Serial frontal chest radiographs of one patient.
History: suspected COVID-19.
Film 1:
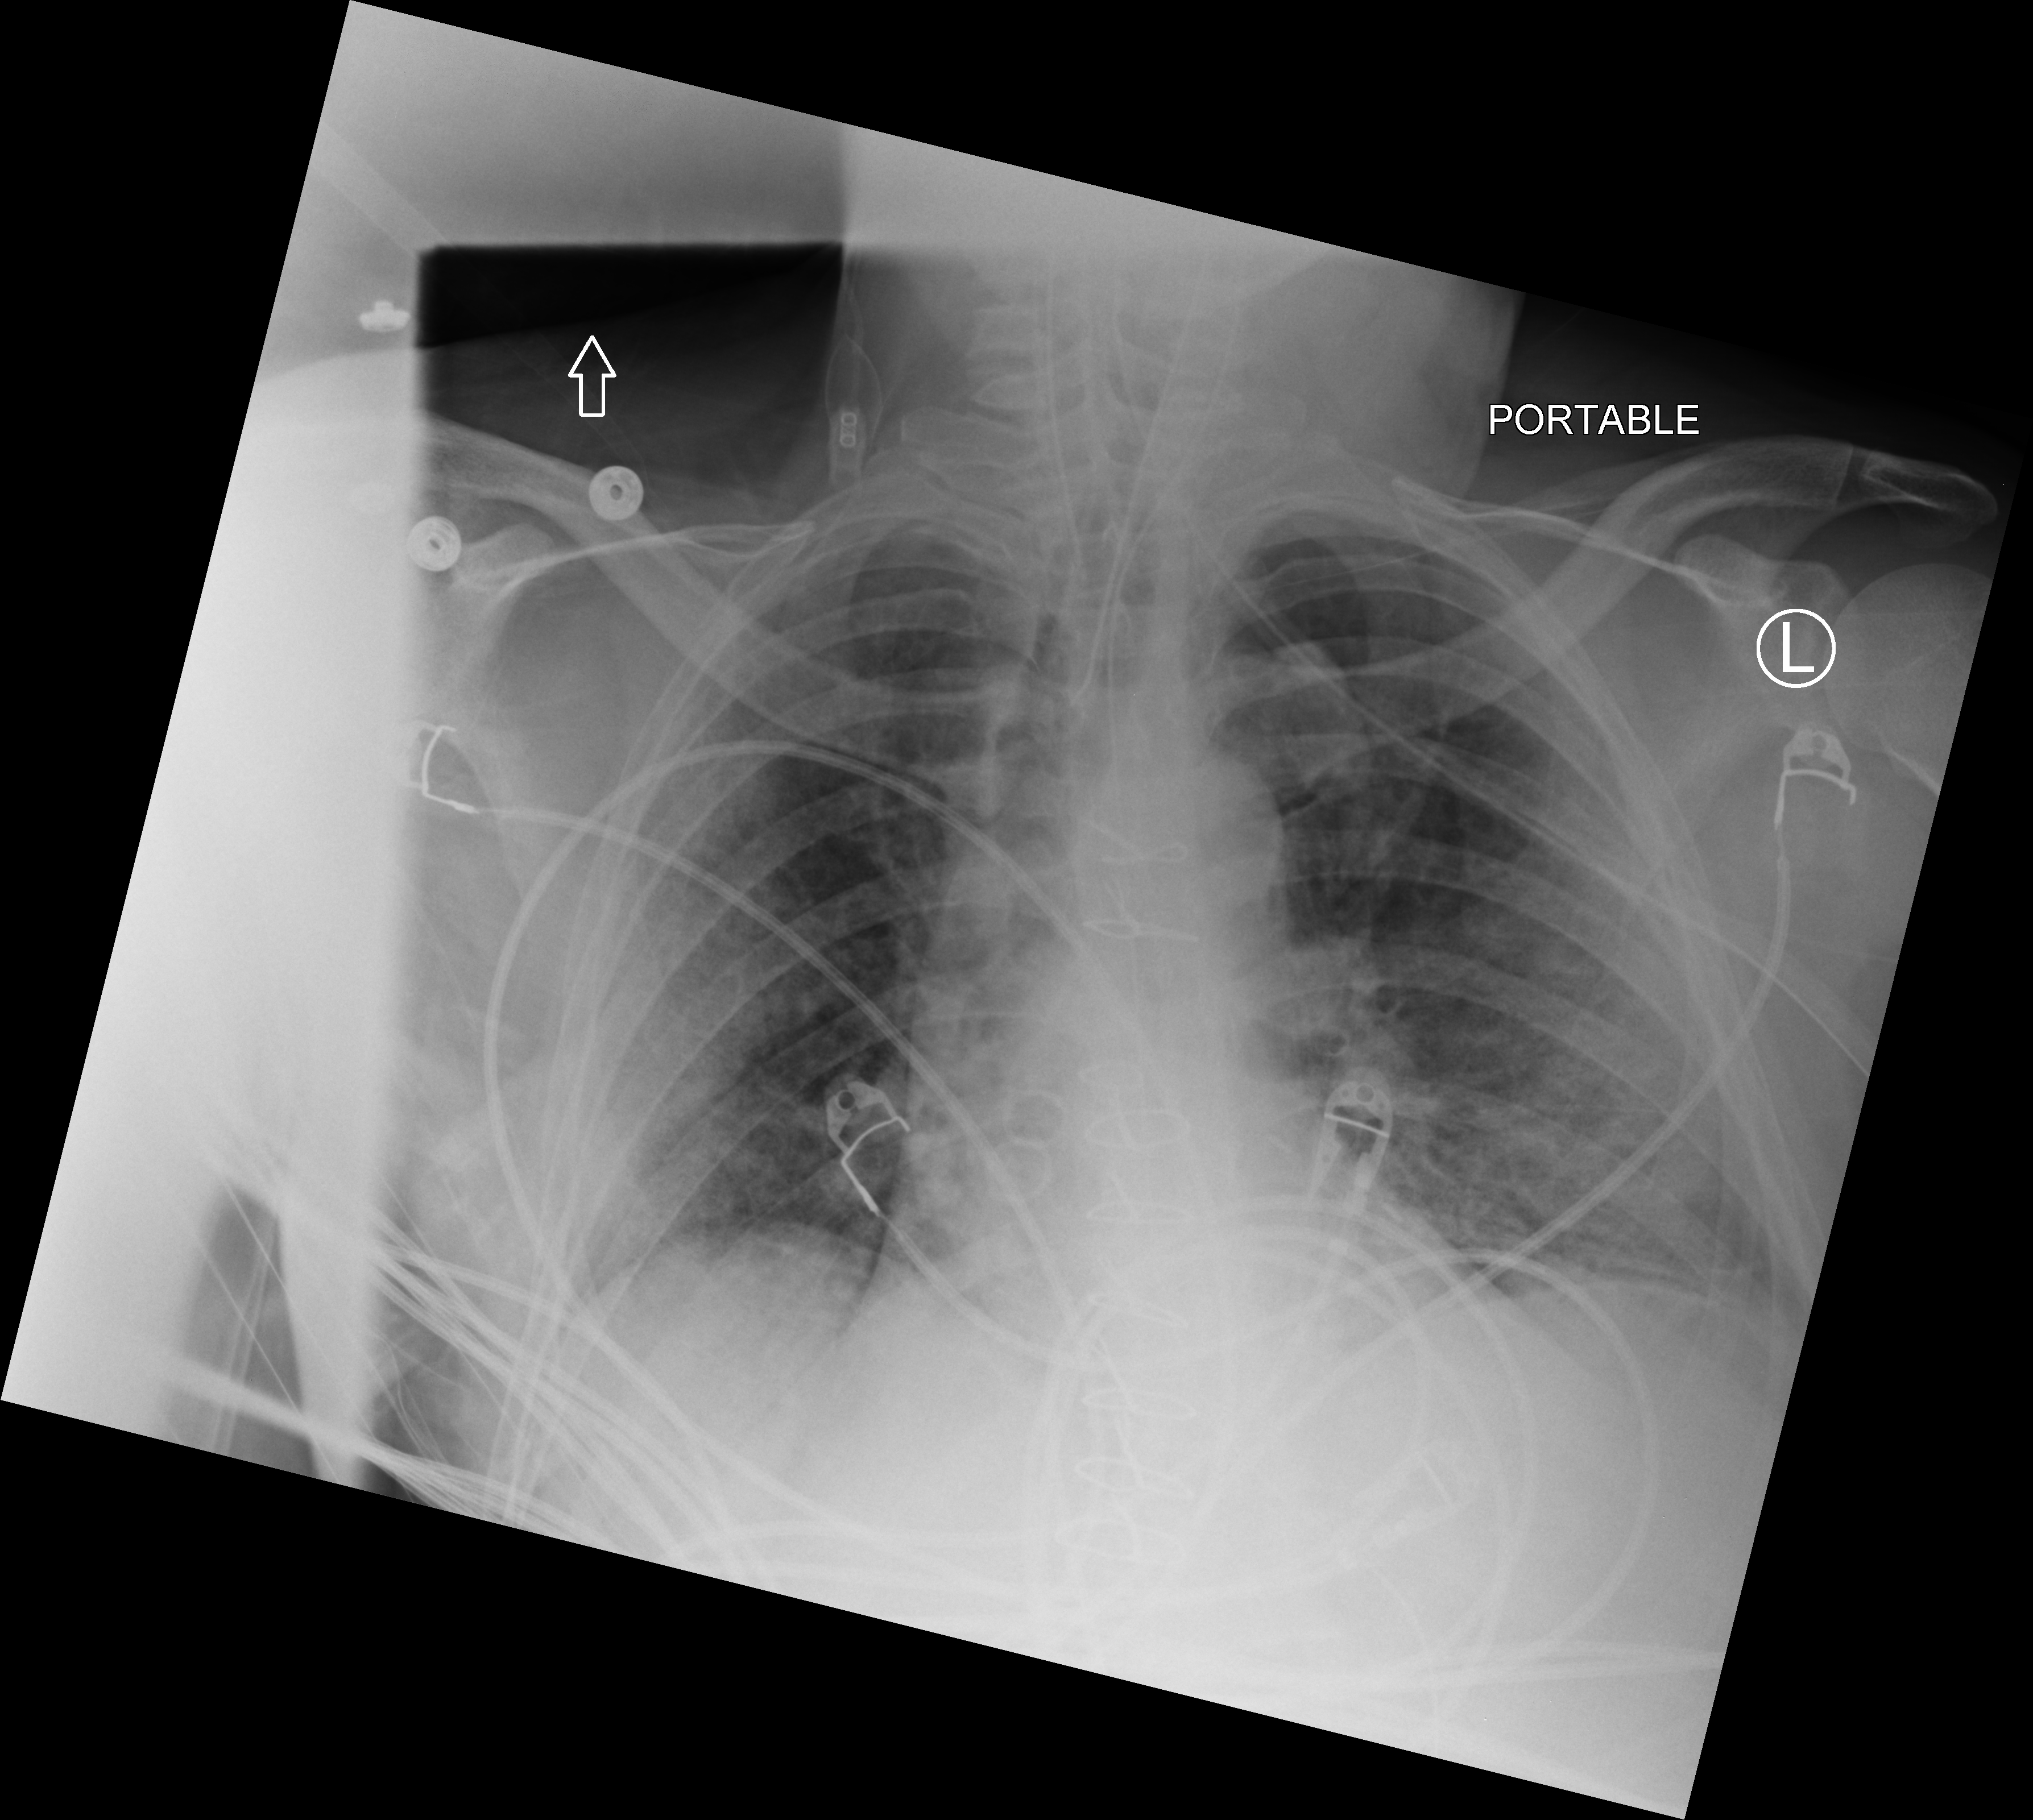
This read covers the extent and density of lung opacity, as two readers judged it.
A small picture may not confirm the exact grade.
Right lung: ground-glass opacity, involving 25–50%. Left lung: ground-glass opacity, involving 25–75% (readers differ).
Note: bilateral peripheral ground-glass opacity.
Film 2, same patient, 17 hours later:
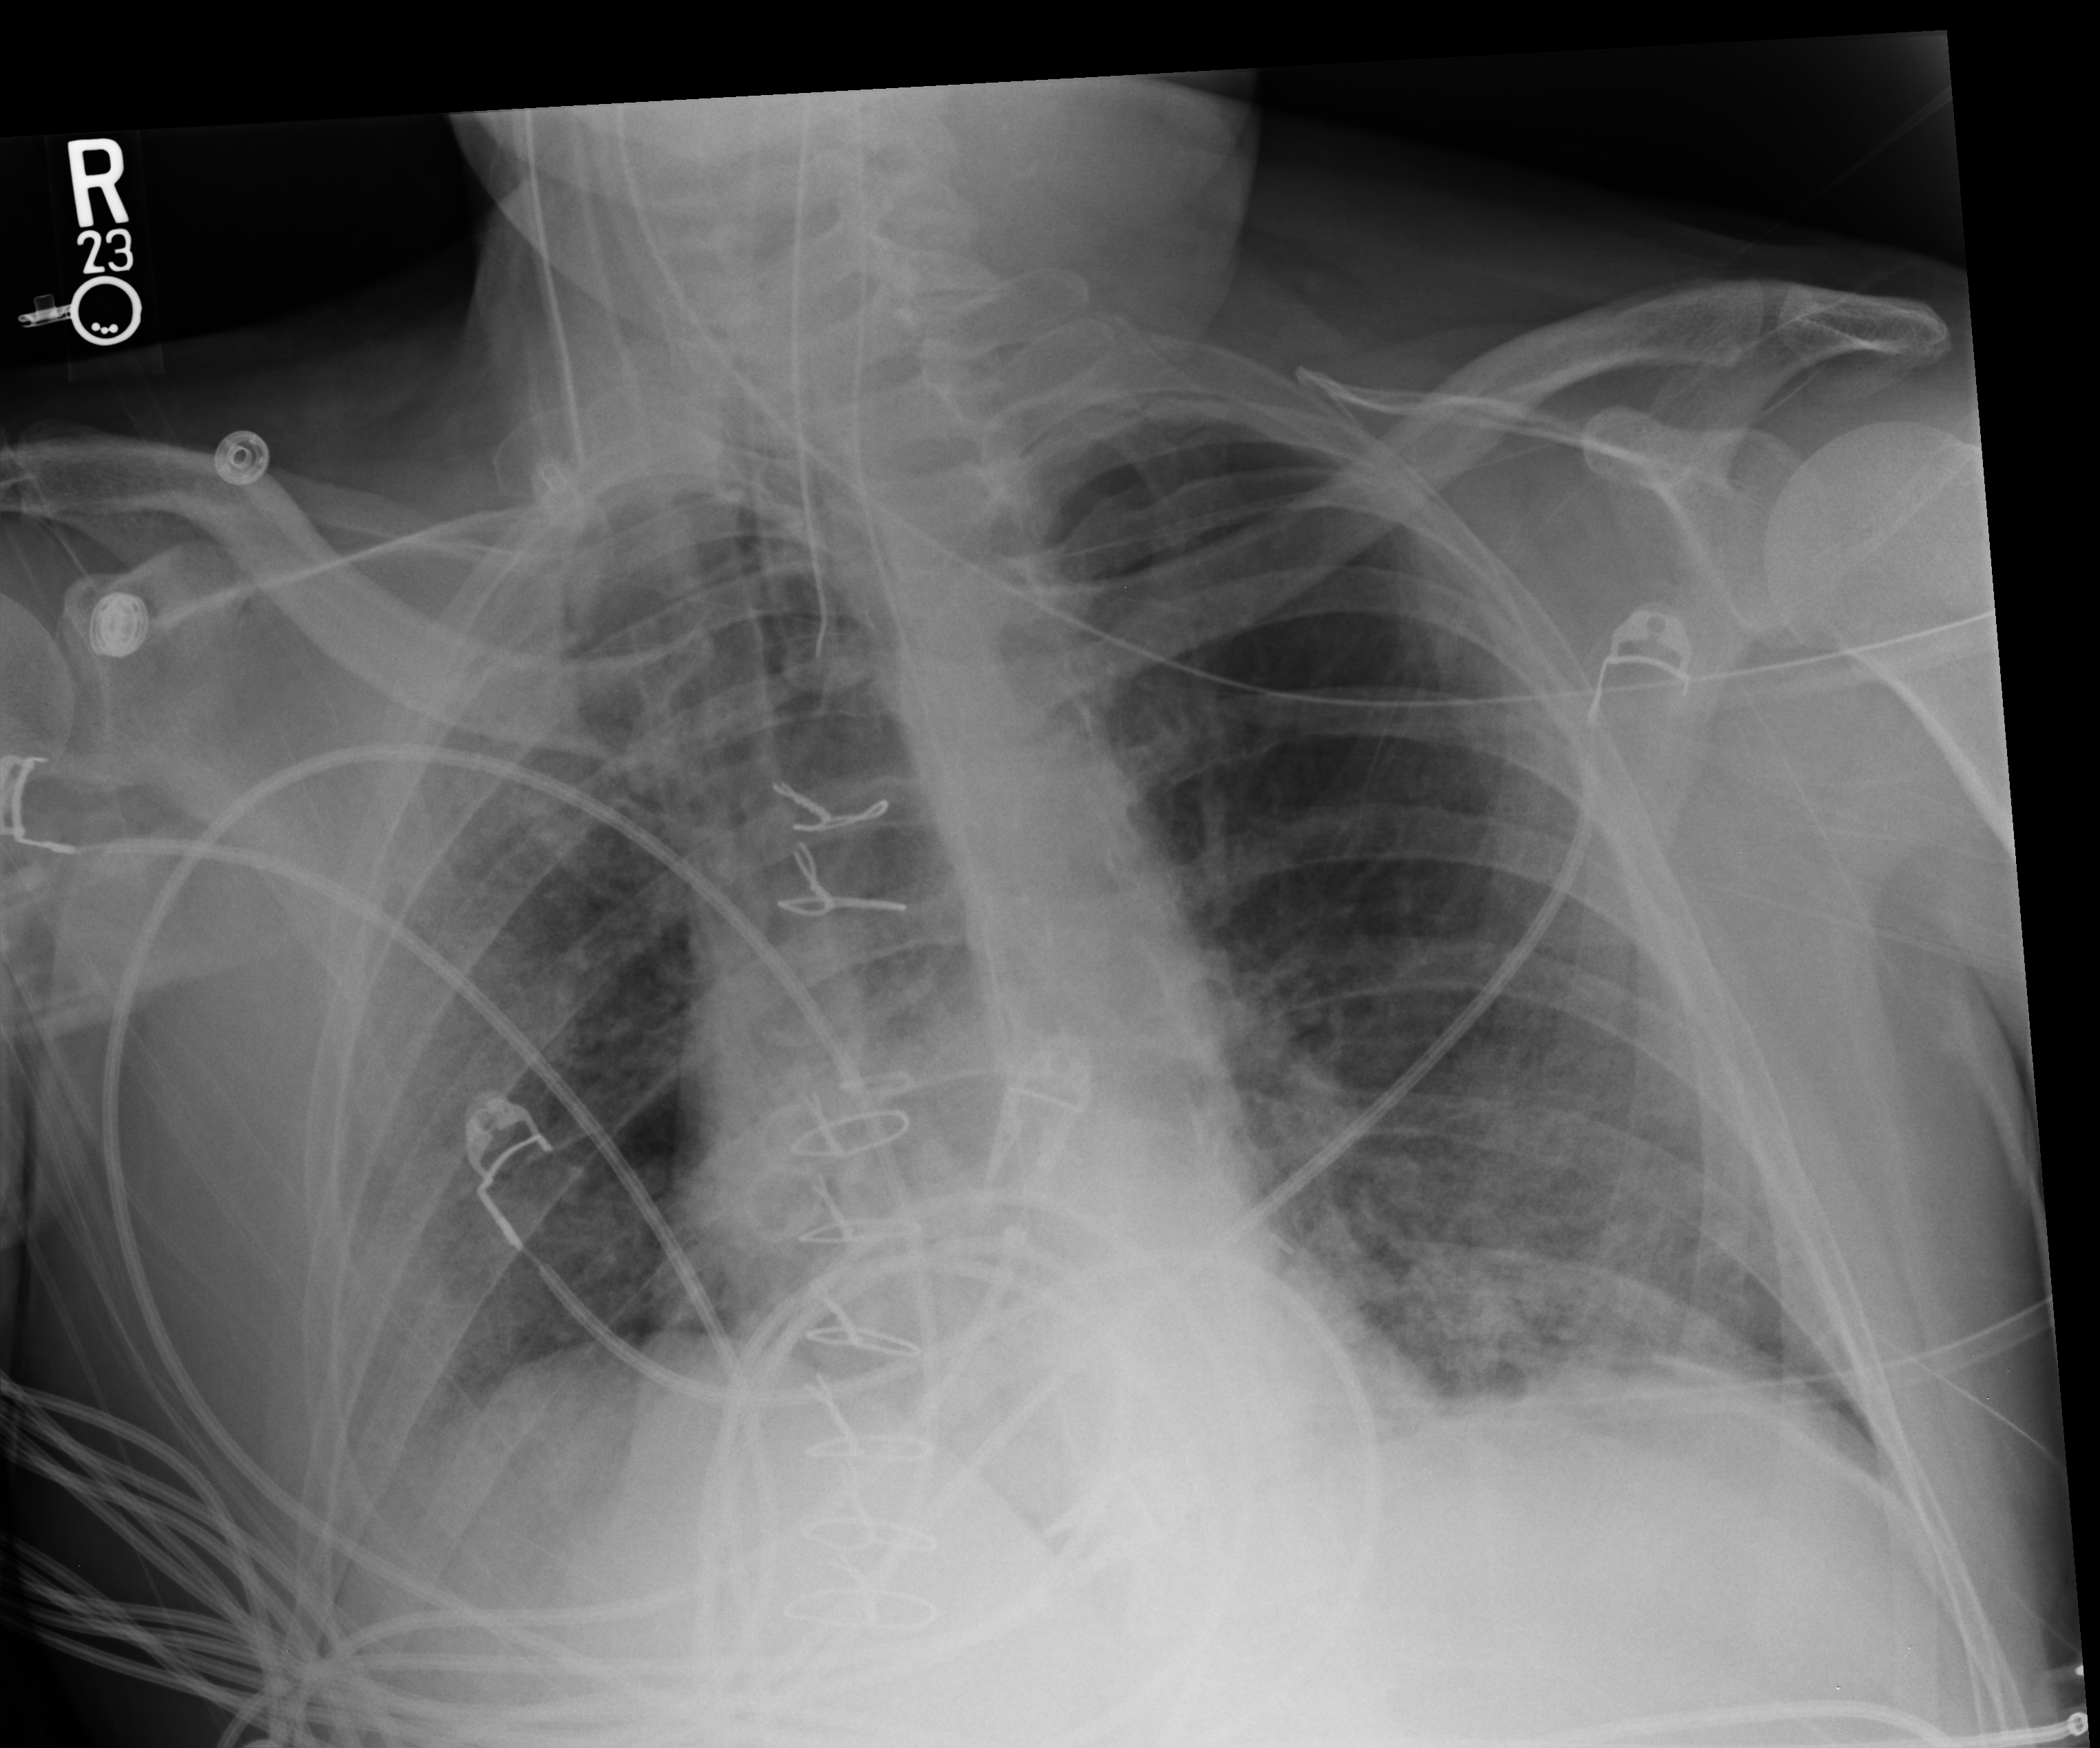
Right lung: ground-glass opacity, involving 25–75% (readers differ). Left lung: ground-glass opacity, involving 25–50%.
Mean total extent is 4.5 of 8 on both the first and the last film.